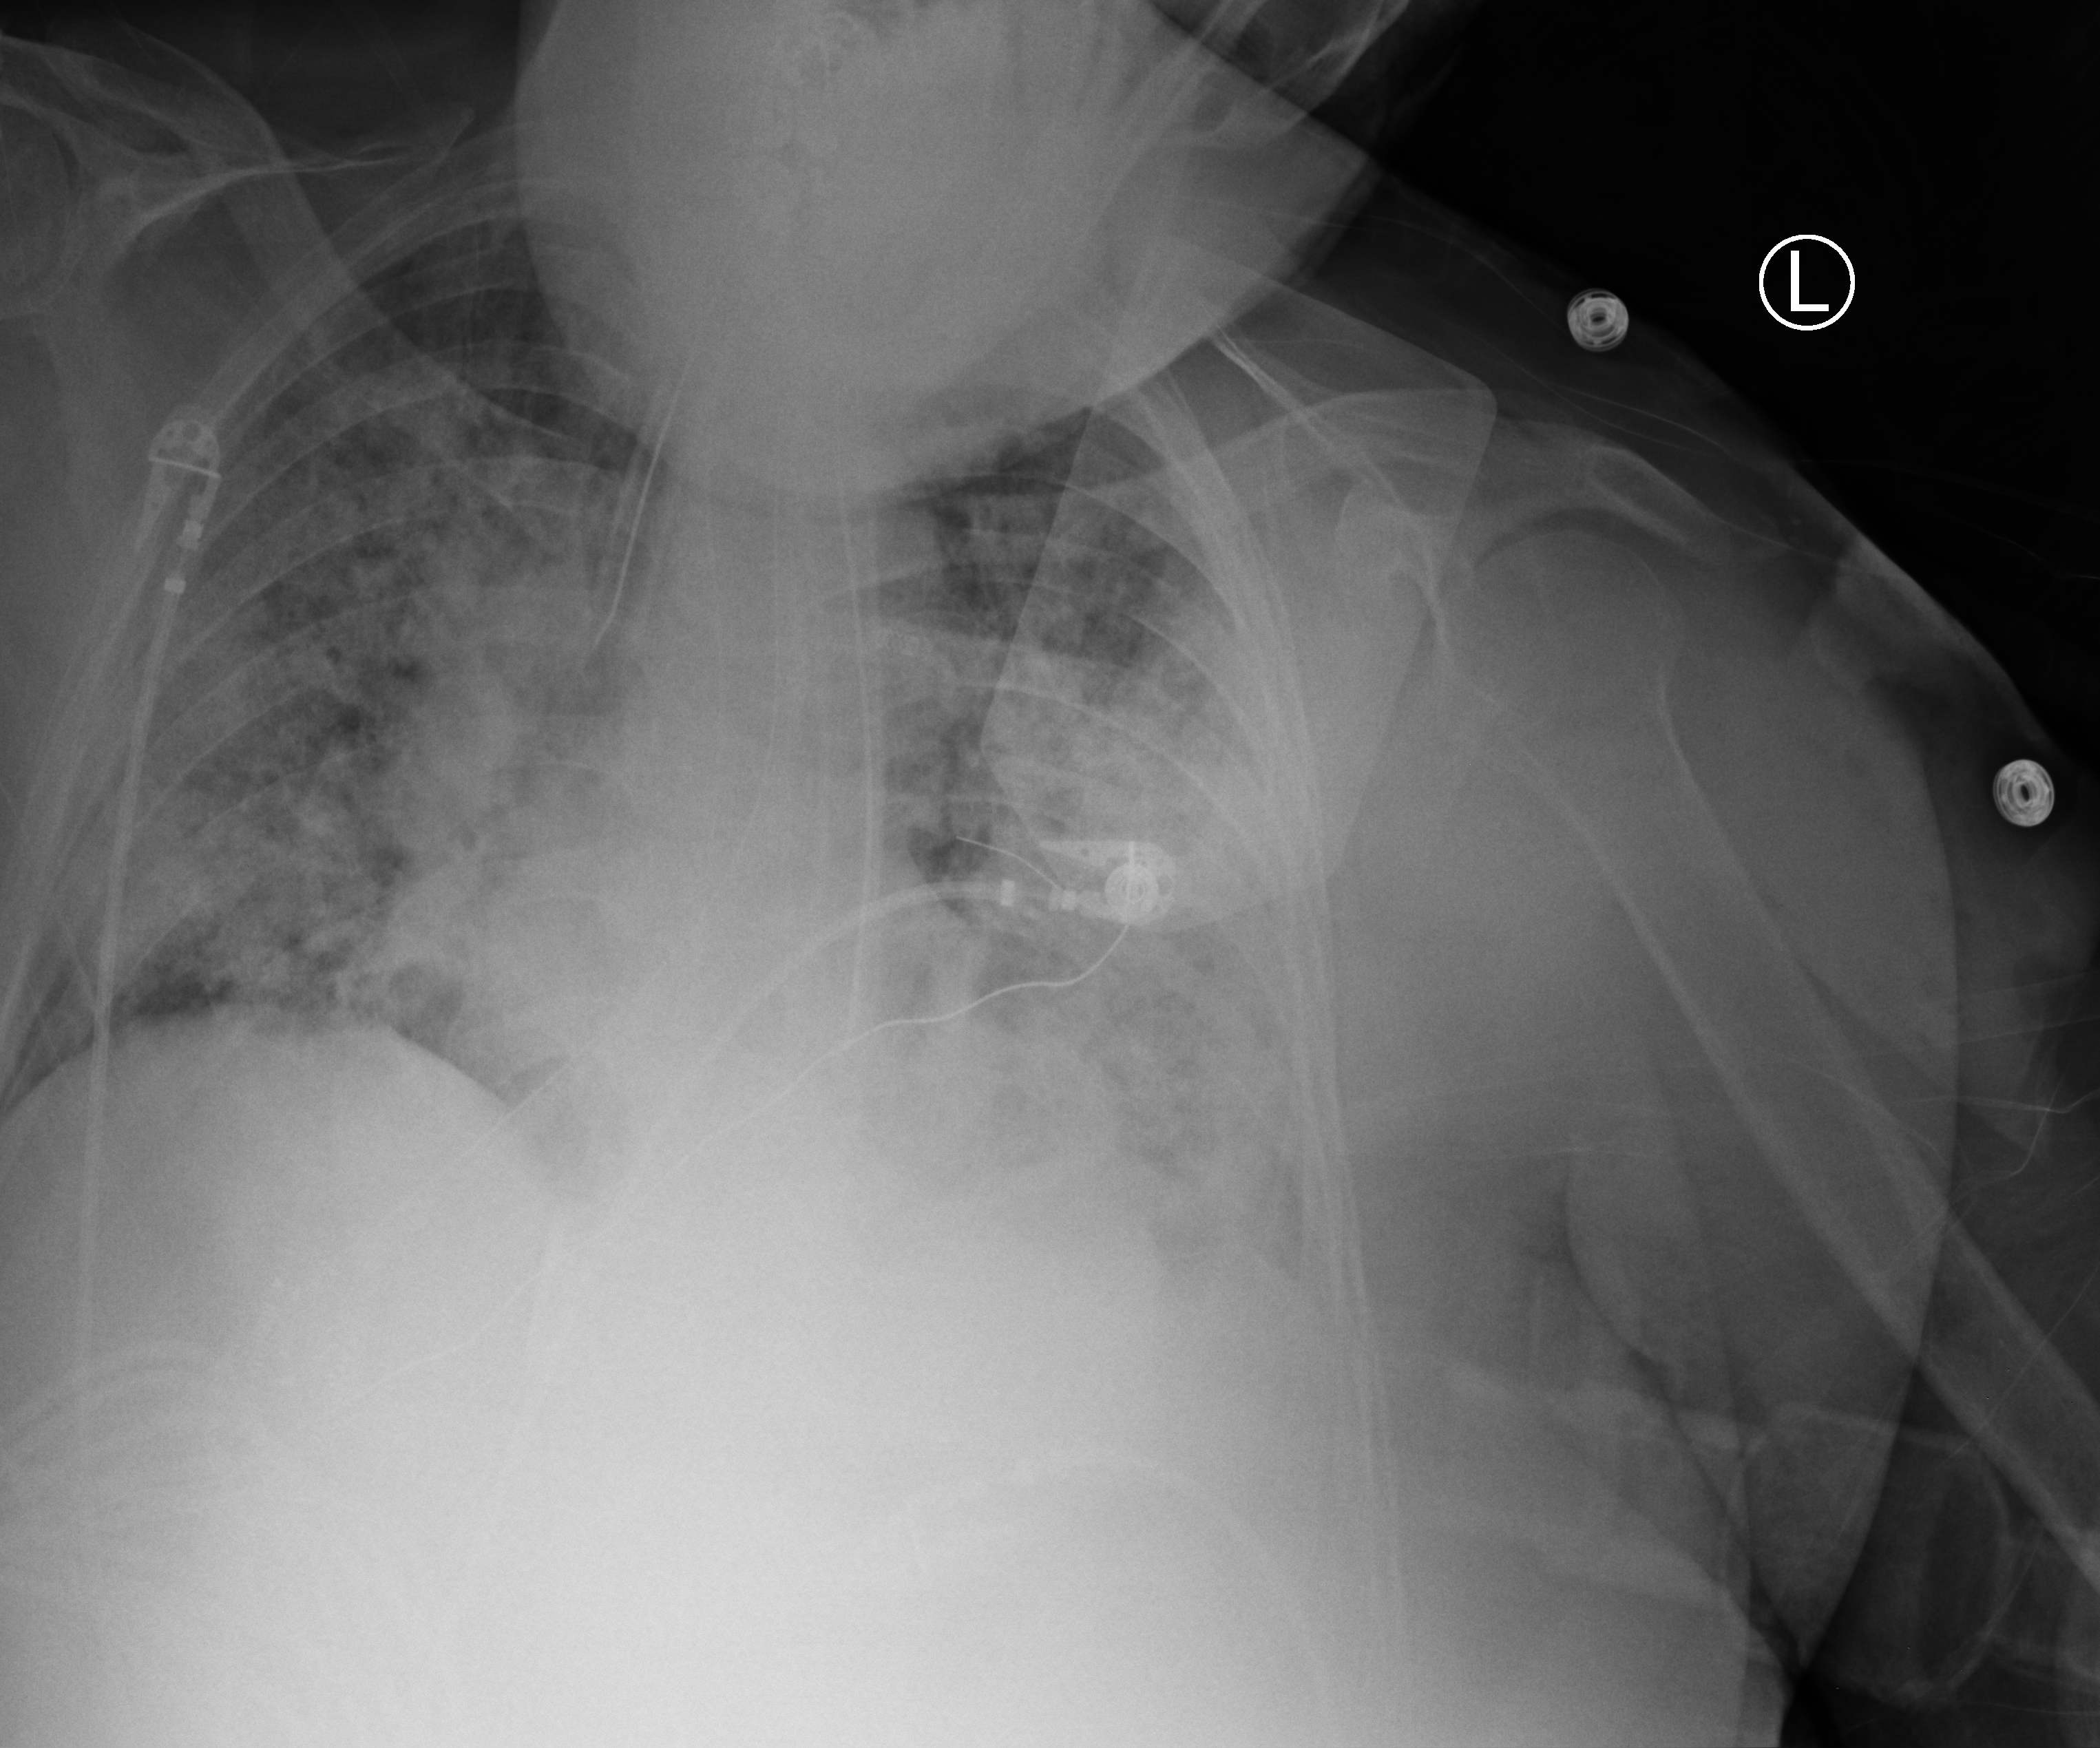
Frontal chest radiograph.
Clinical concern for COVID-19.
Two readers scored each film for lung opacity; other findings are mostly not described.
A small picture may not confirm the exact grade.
Right lung: mixed opacity, mostly consolidation, involving over 75%. Left lung: mixed opacity, mostly consolidation, involving over 75%.
Note: the chin obscures the apex.